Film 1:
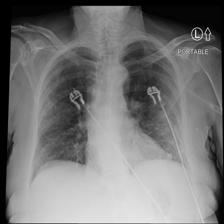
Frontal chest film.
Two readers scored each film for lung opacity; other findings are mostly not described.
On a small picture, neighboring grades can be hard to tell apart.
Right lung: ground-glass opacity, involving 25–50%. Left lung: one reader saw mixed opacity, mostly ground-glass, involving 25–50%; the other saw ground-glass opacity, involving 25–50%.
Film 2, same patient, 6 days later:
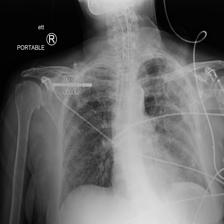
Right lung: mixed opacity, mostly ground-glass, involving 51–100% (readers differ). Left lung: one reader saw mixed opacity, mostly ground-glass, involving 51–75%; the other saw mixed opacity, mostly consolidation, involving over 75%.
Mean total extent rose from 4 of 8 on the first film to 7 on the last.